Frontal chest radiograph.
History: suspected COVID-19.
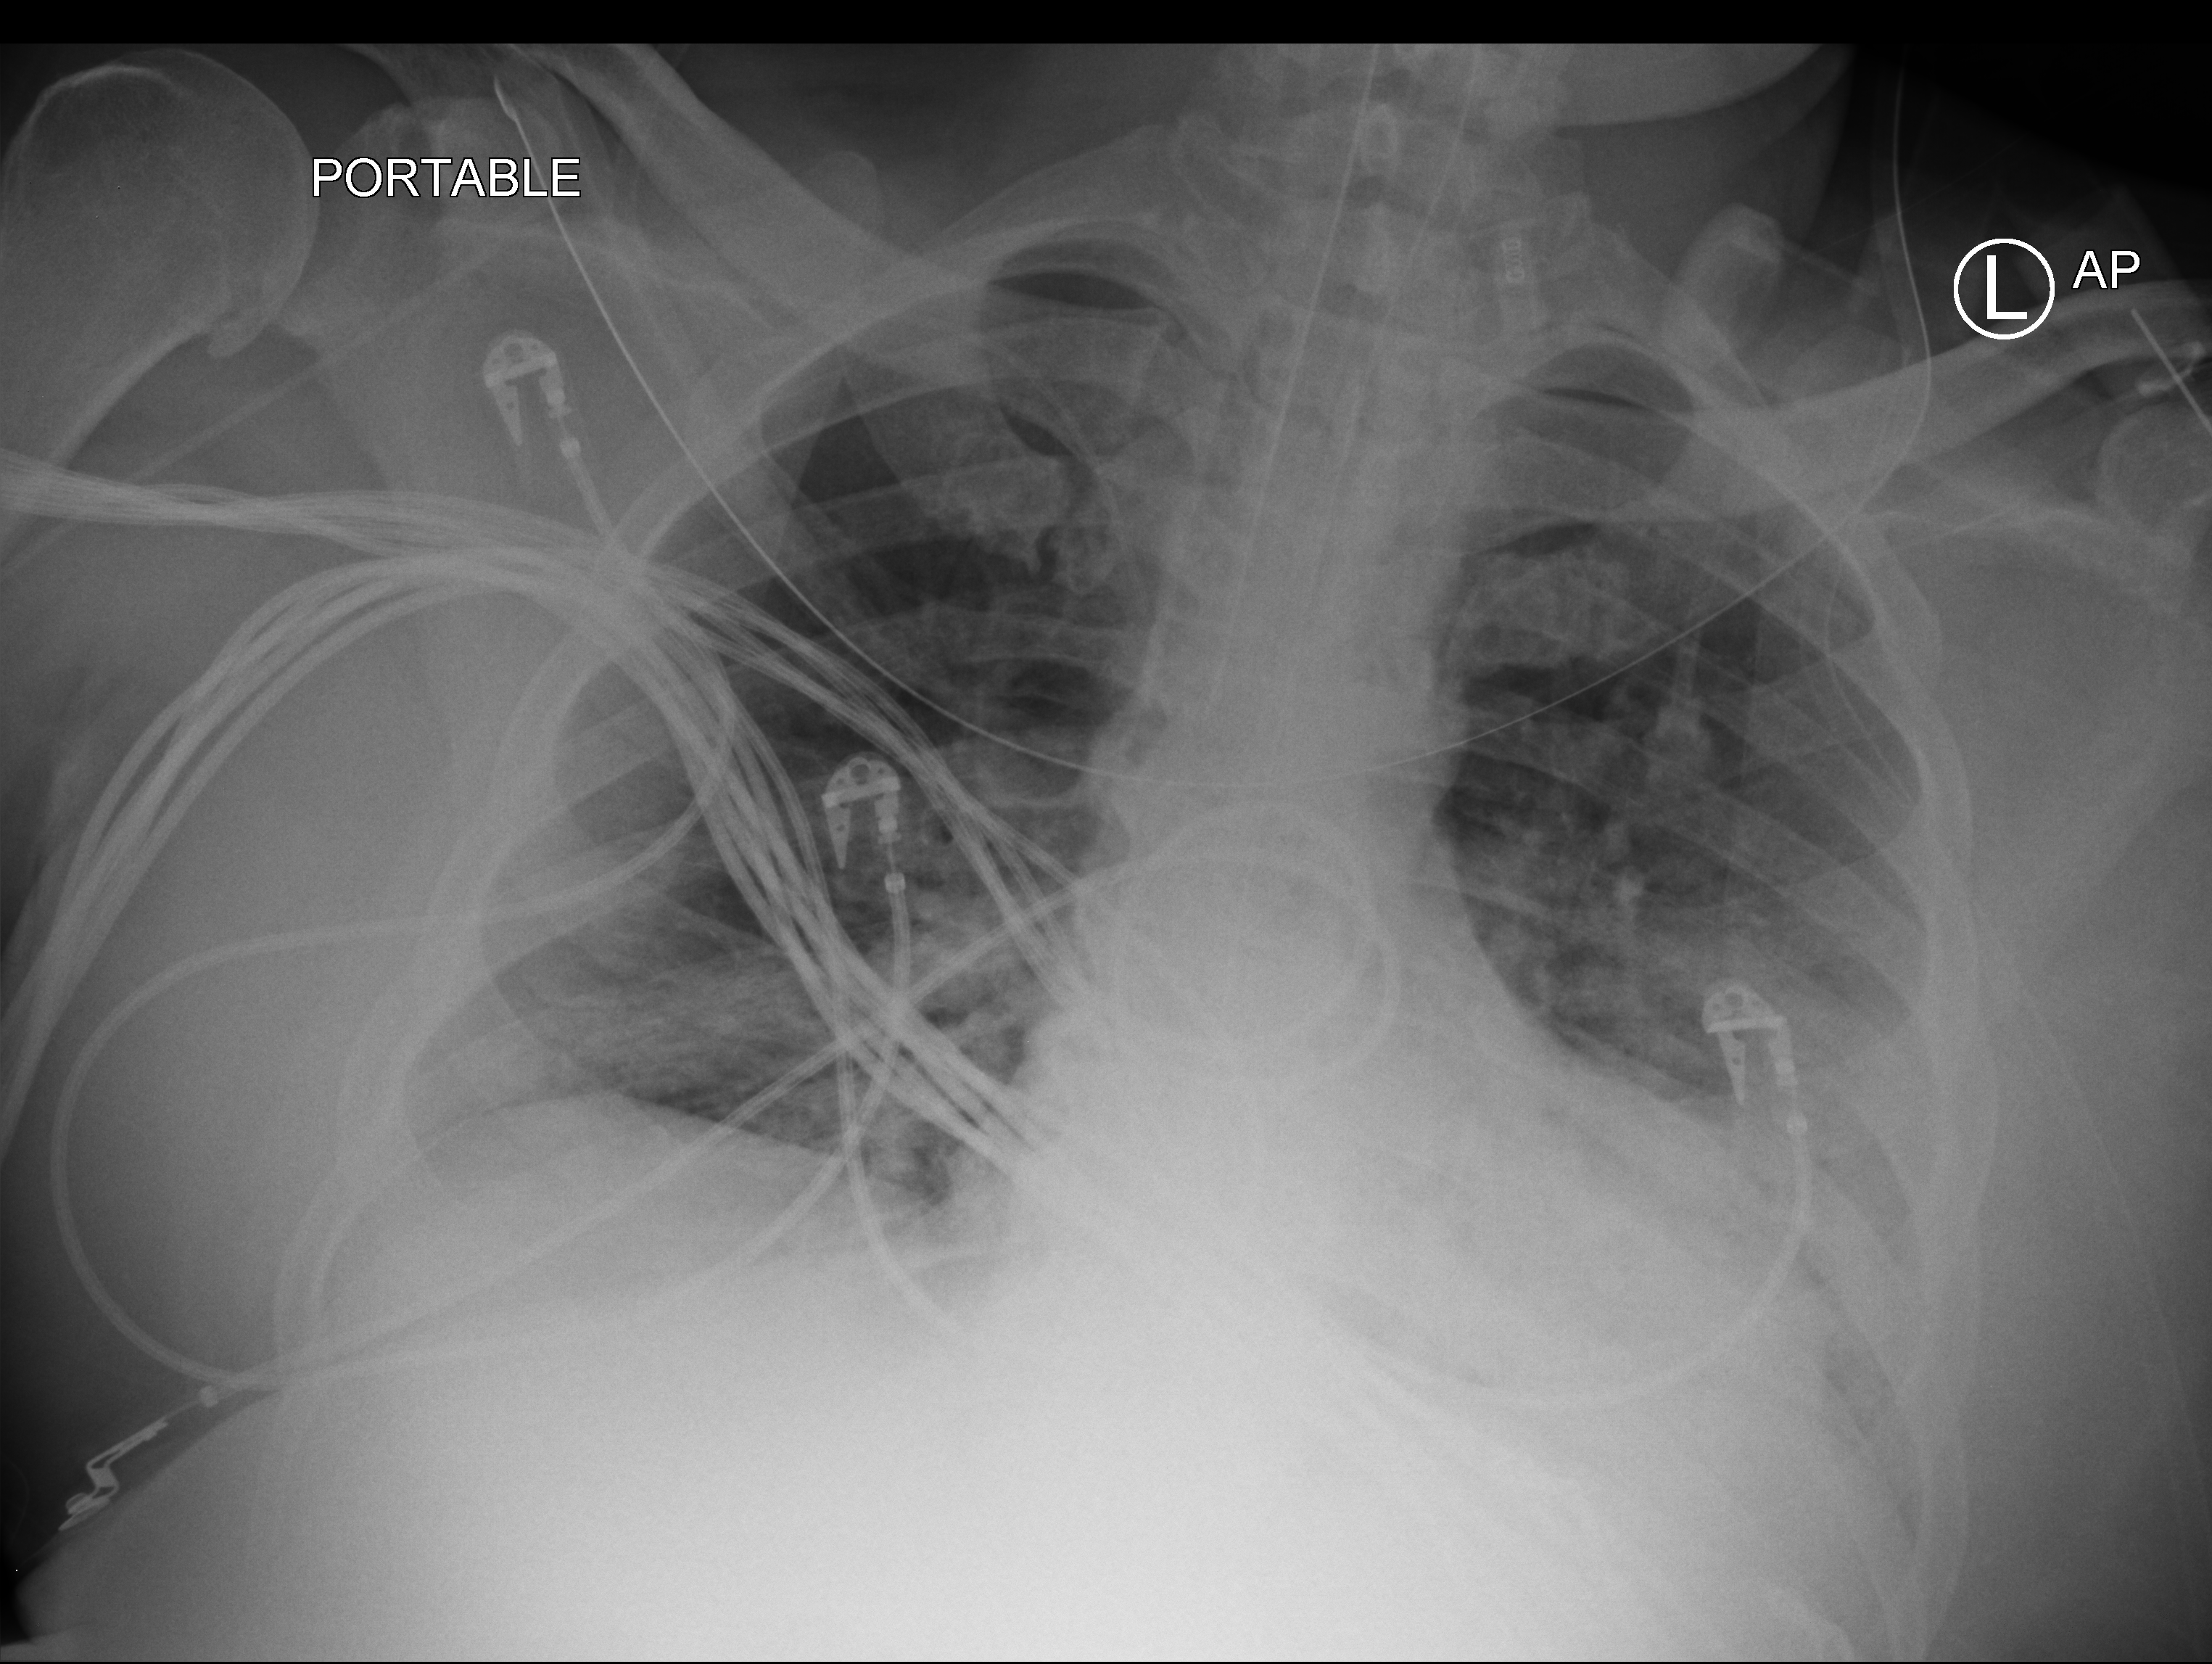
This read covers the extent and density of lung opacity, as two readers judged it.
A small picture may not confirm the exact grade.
Right lung: ground-glass opacity, involving under 25%. Left lung: one reader saw mixed opacity, mostly consolidation, involving 25–50%; the other saw ground-glass opacity, involving 25–50%.